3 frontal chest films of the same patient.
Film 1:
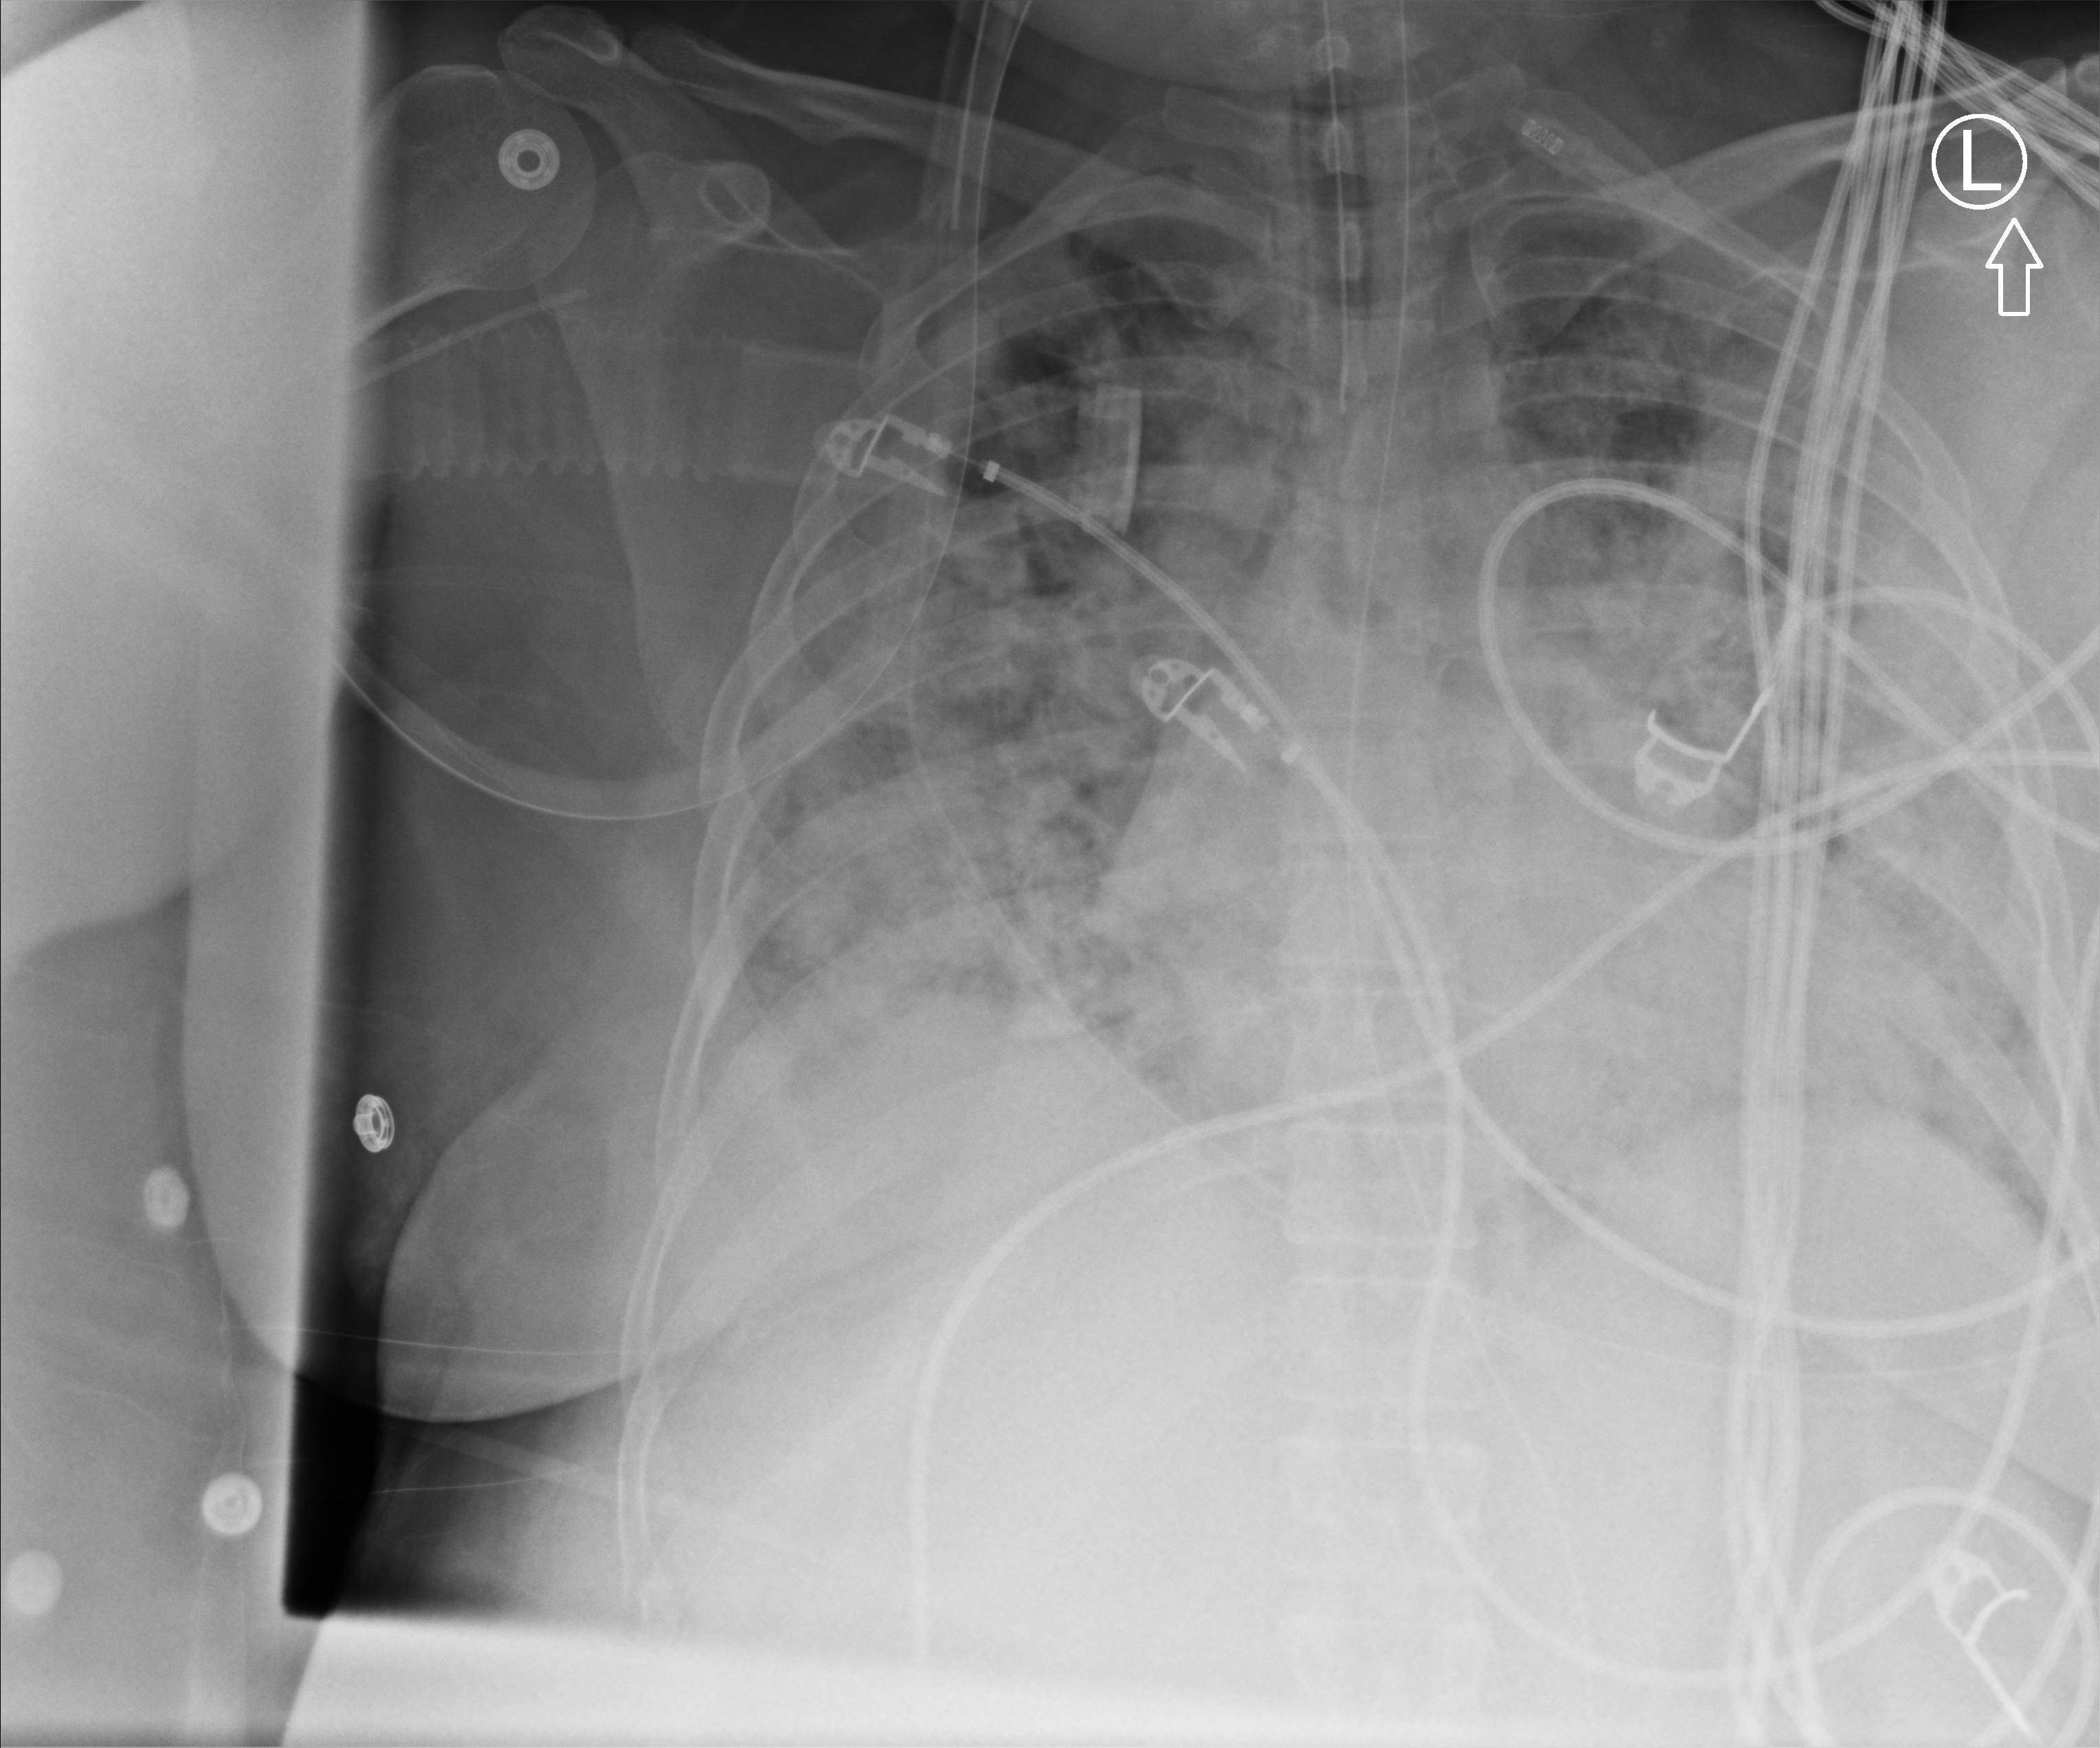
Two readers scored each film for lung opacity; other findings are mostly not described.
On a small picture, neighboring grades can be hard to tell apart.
Right lung: the densest grade of opacity (grade 4, white-out), involving over 75%. Left lung: the densest grade of opacity (grade 4, white-out), involving over 75%.
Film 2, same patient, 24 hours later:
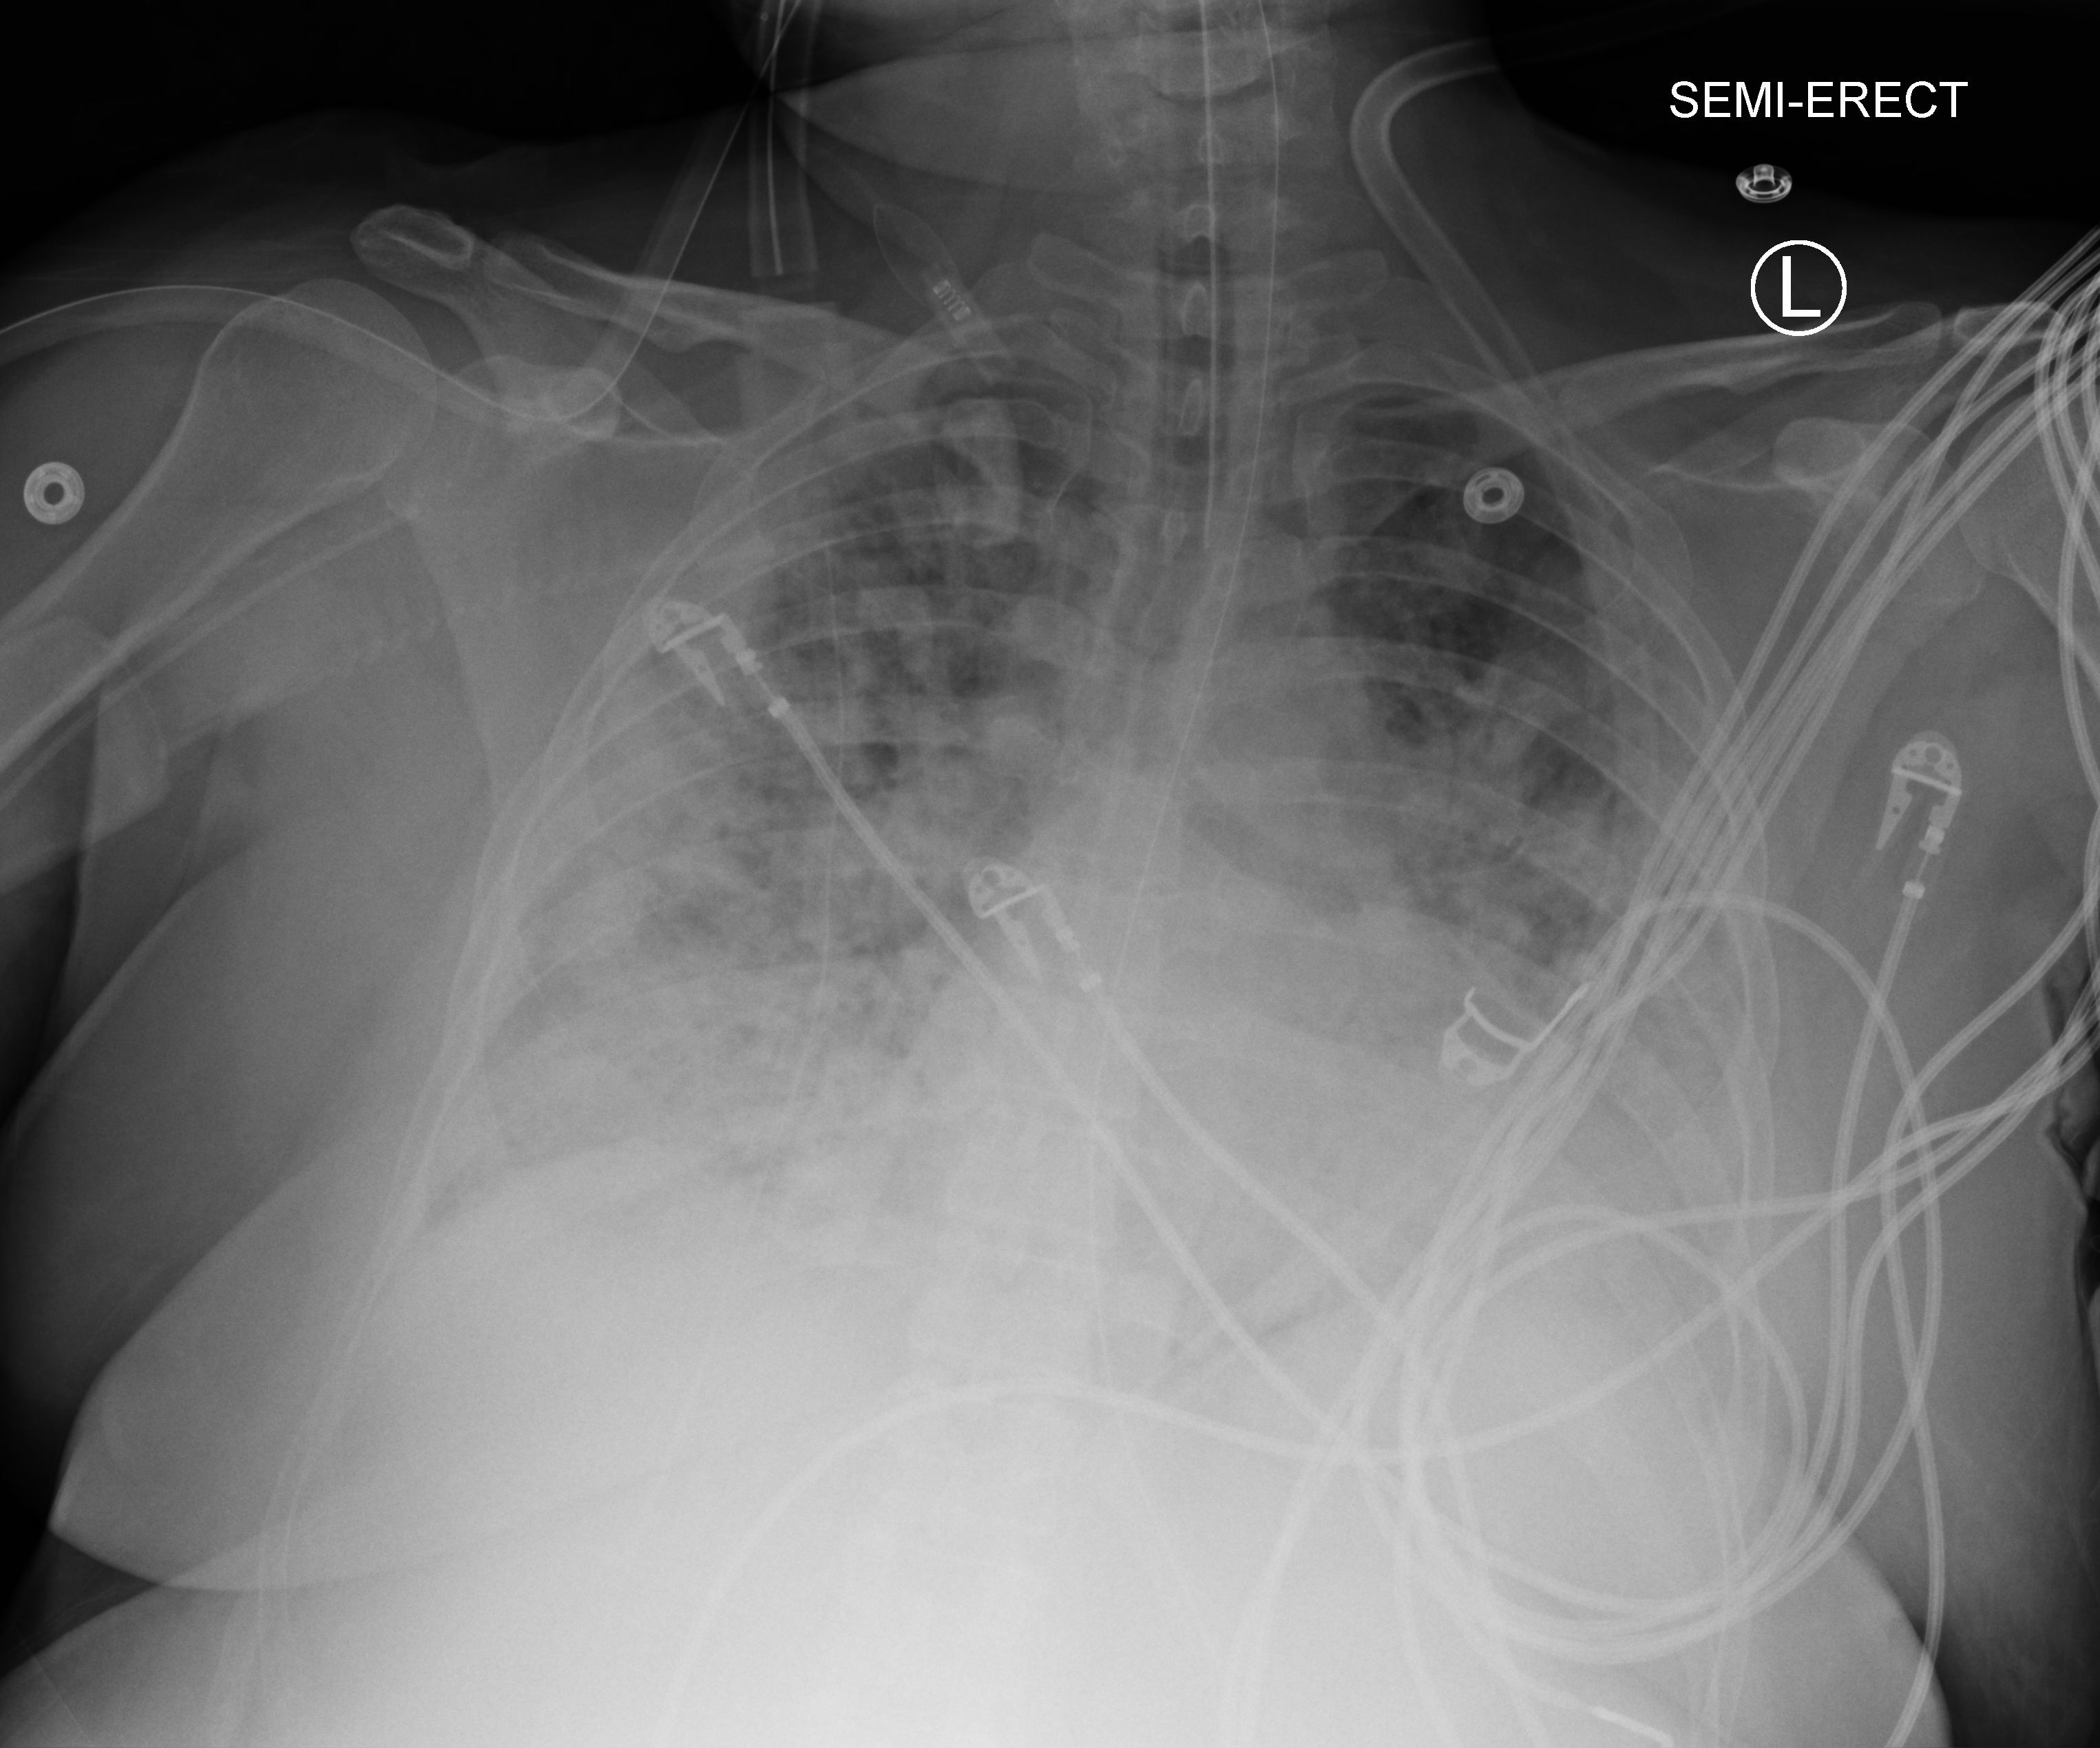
Right lung: the densest grade of opacity (grade 4, white-out), involving over 75%. Left lung: the densest grade of opacity (grade 4, white-out), involving over 75%.
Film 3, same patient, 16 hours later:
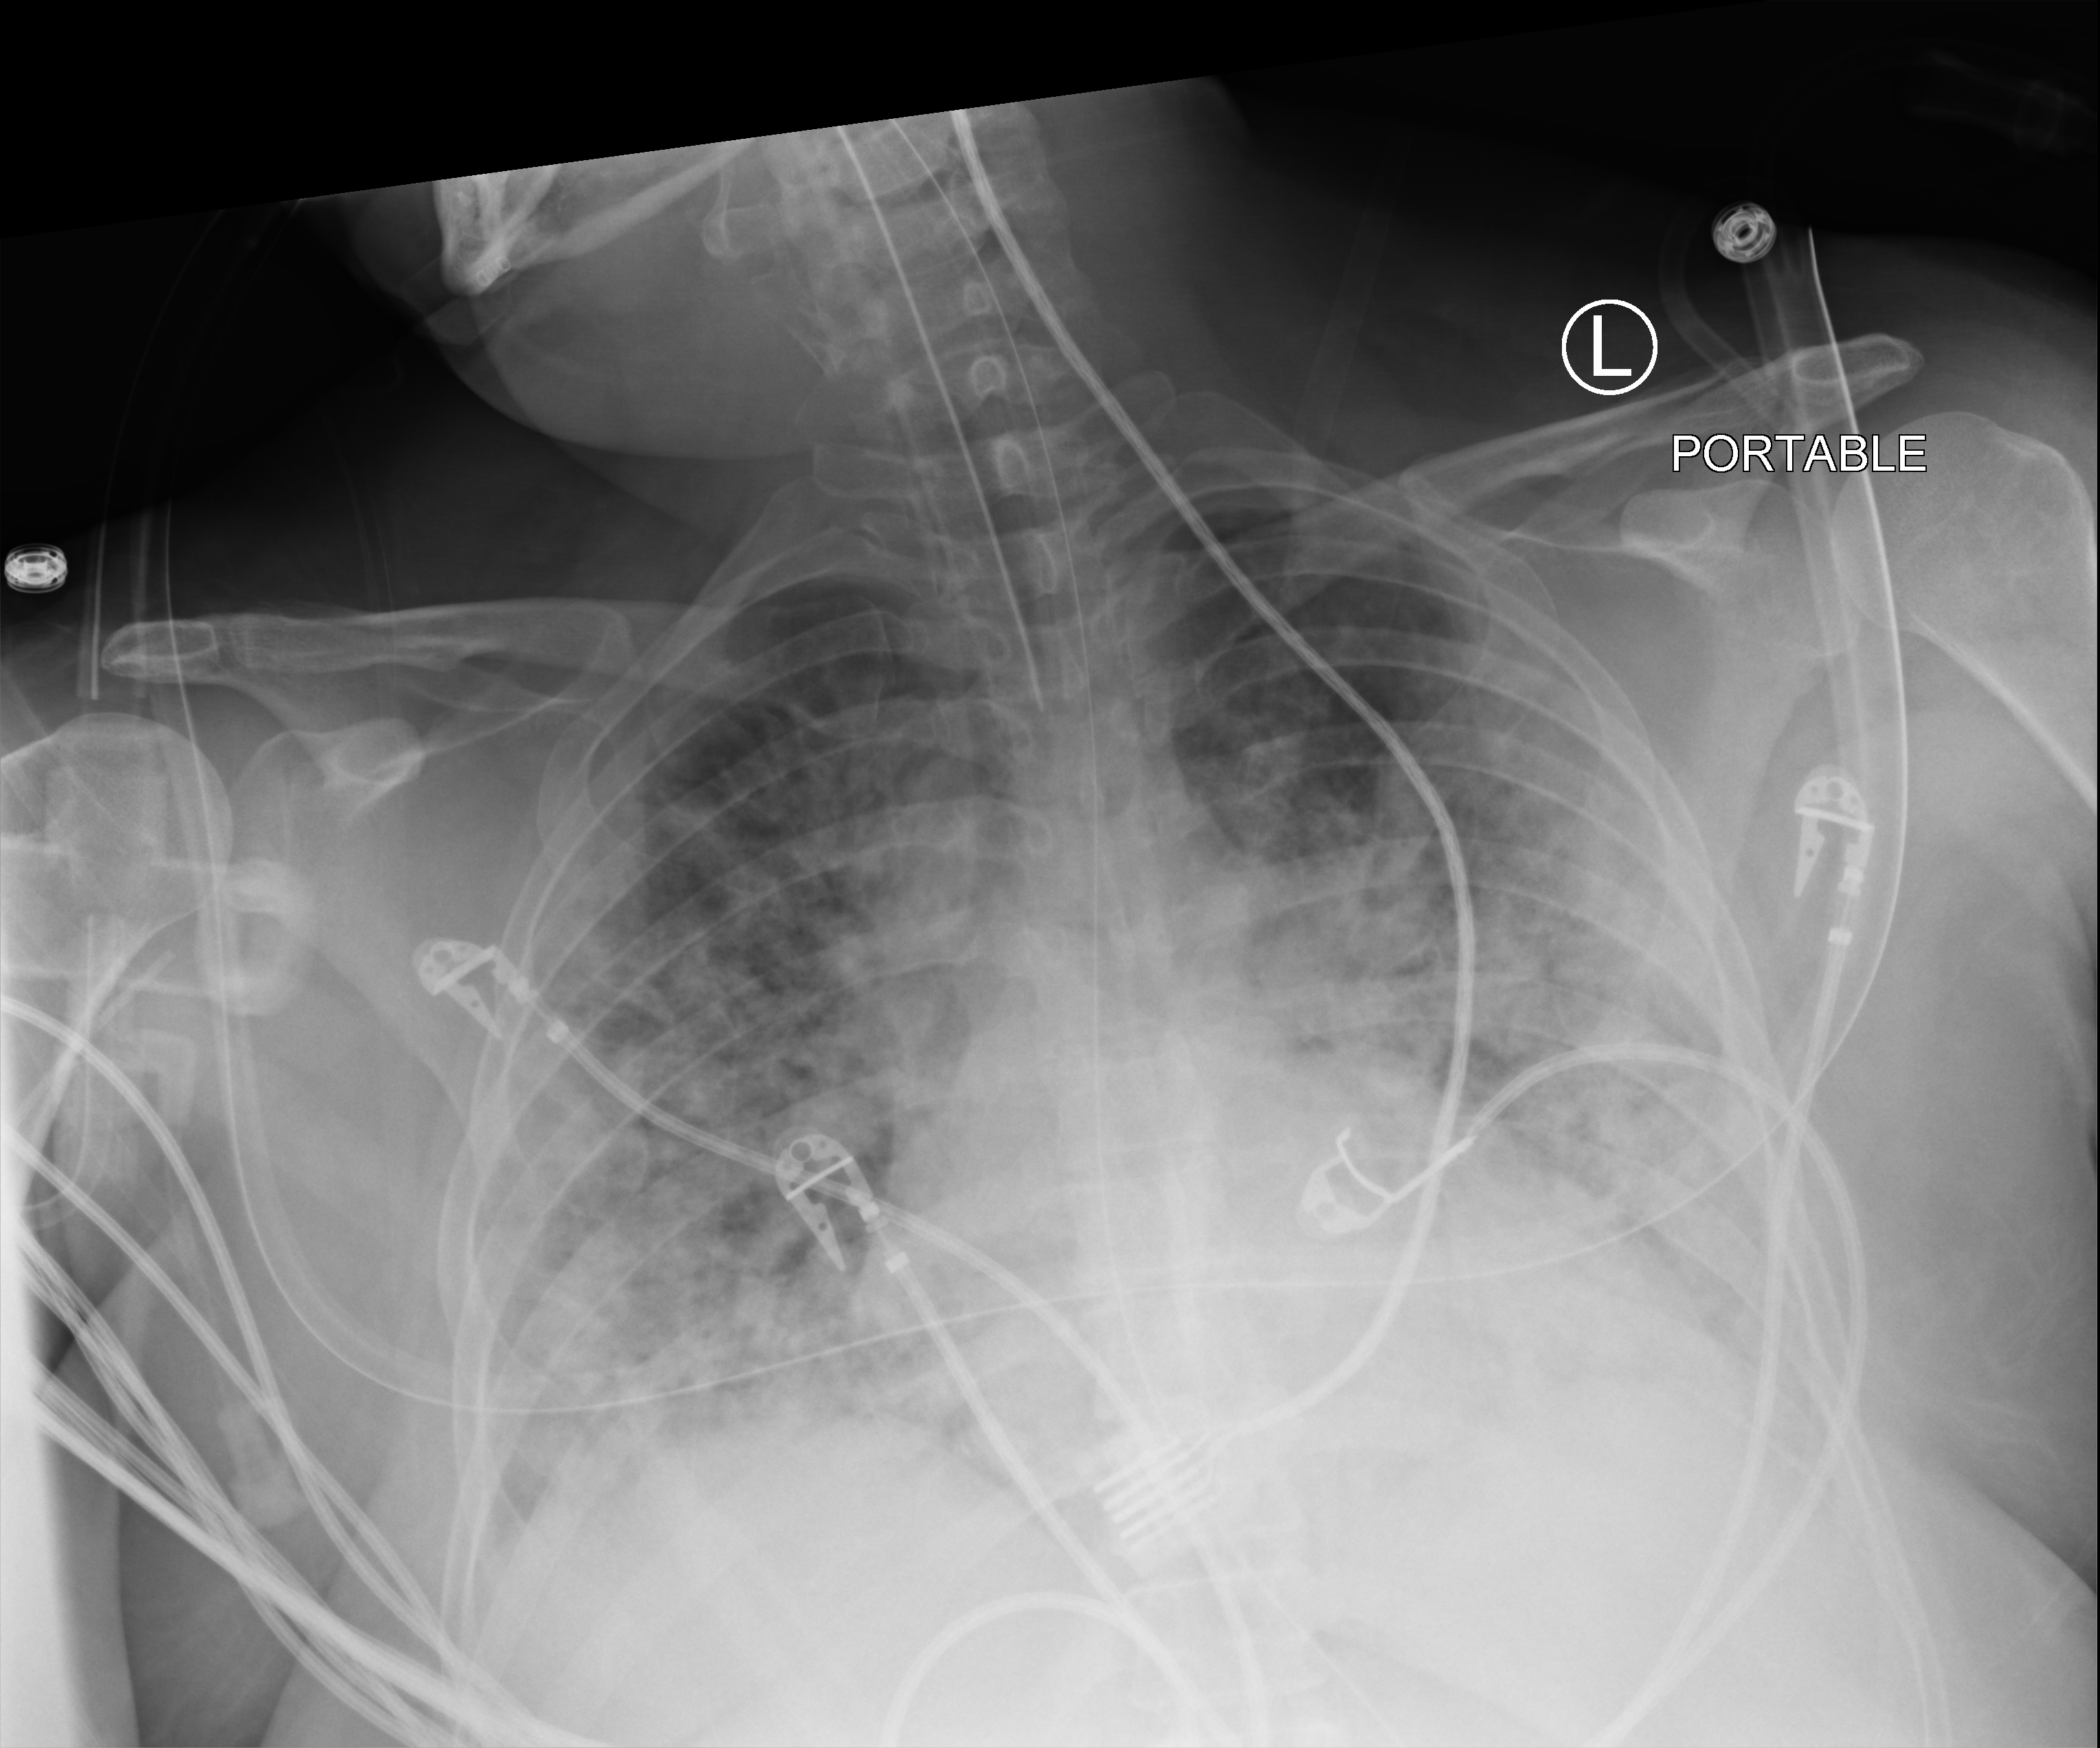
Right lung: mixed opacity, mostly consolidation, involving over 75%. Left lung: mixed opacity, mostly consolidation, involving over 75%.
Mean total extent is 8 of 8 on both the first and the last film.